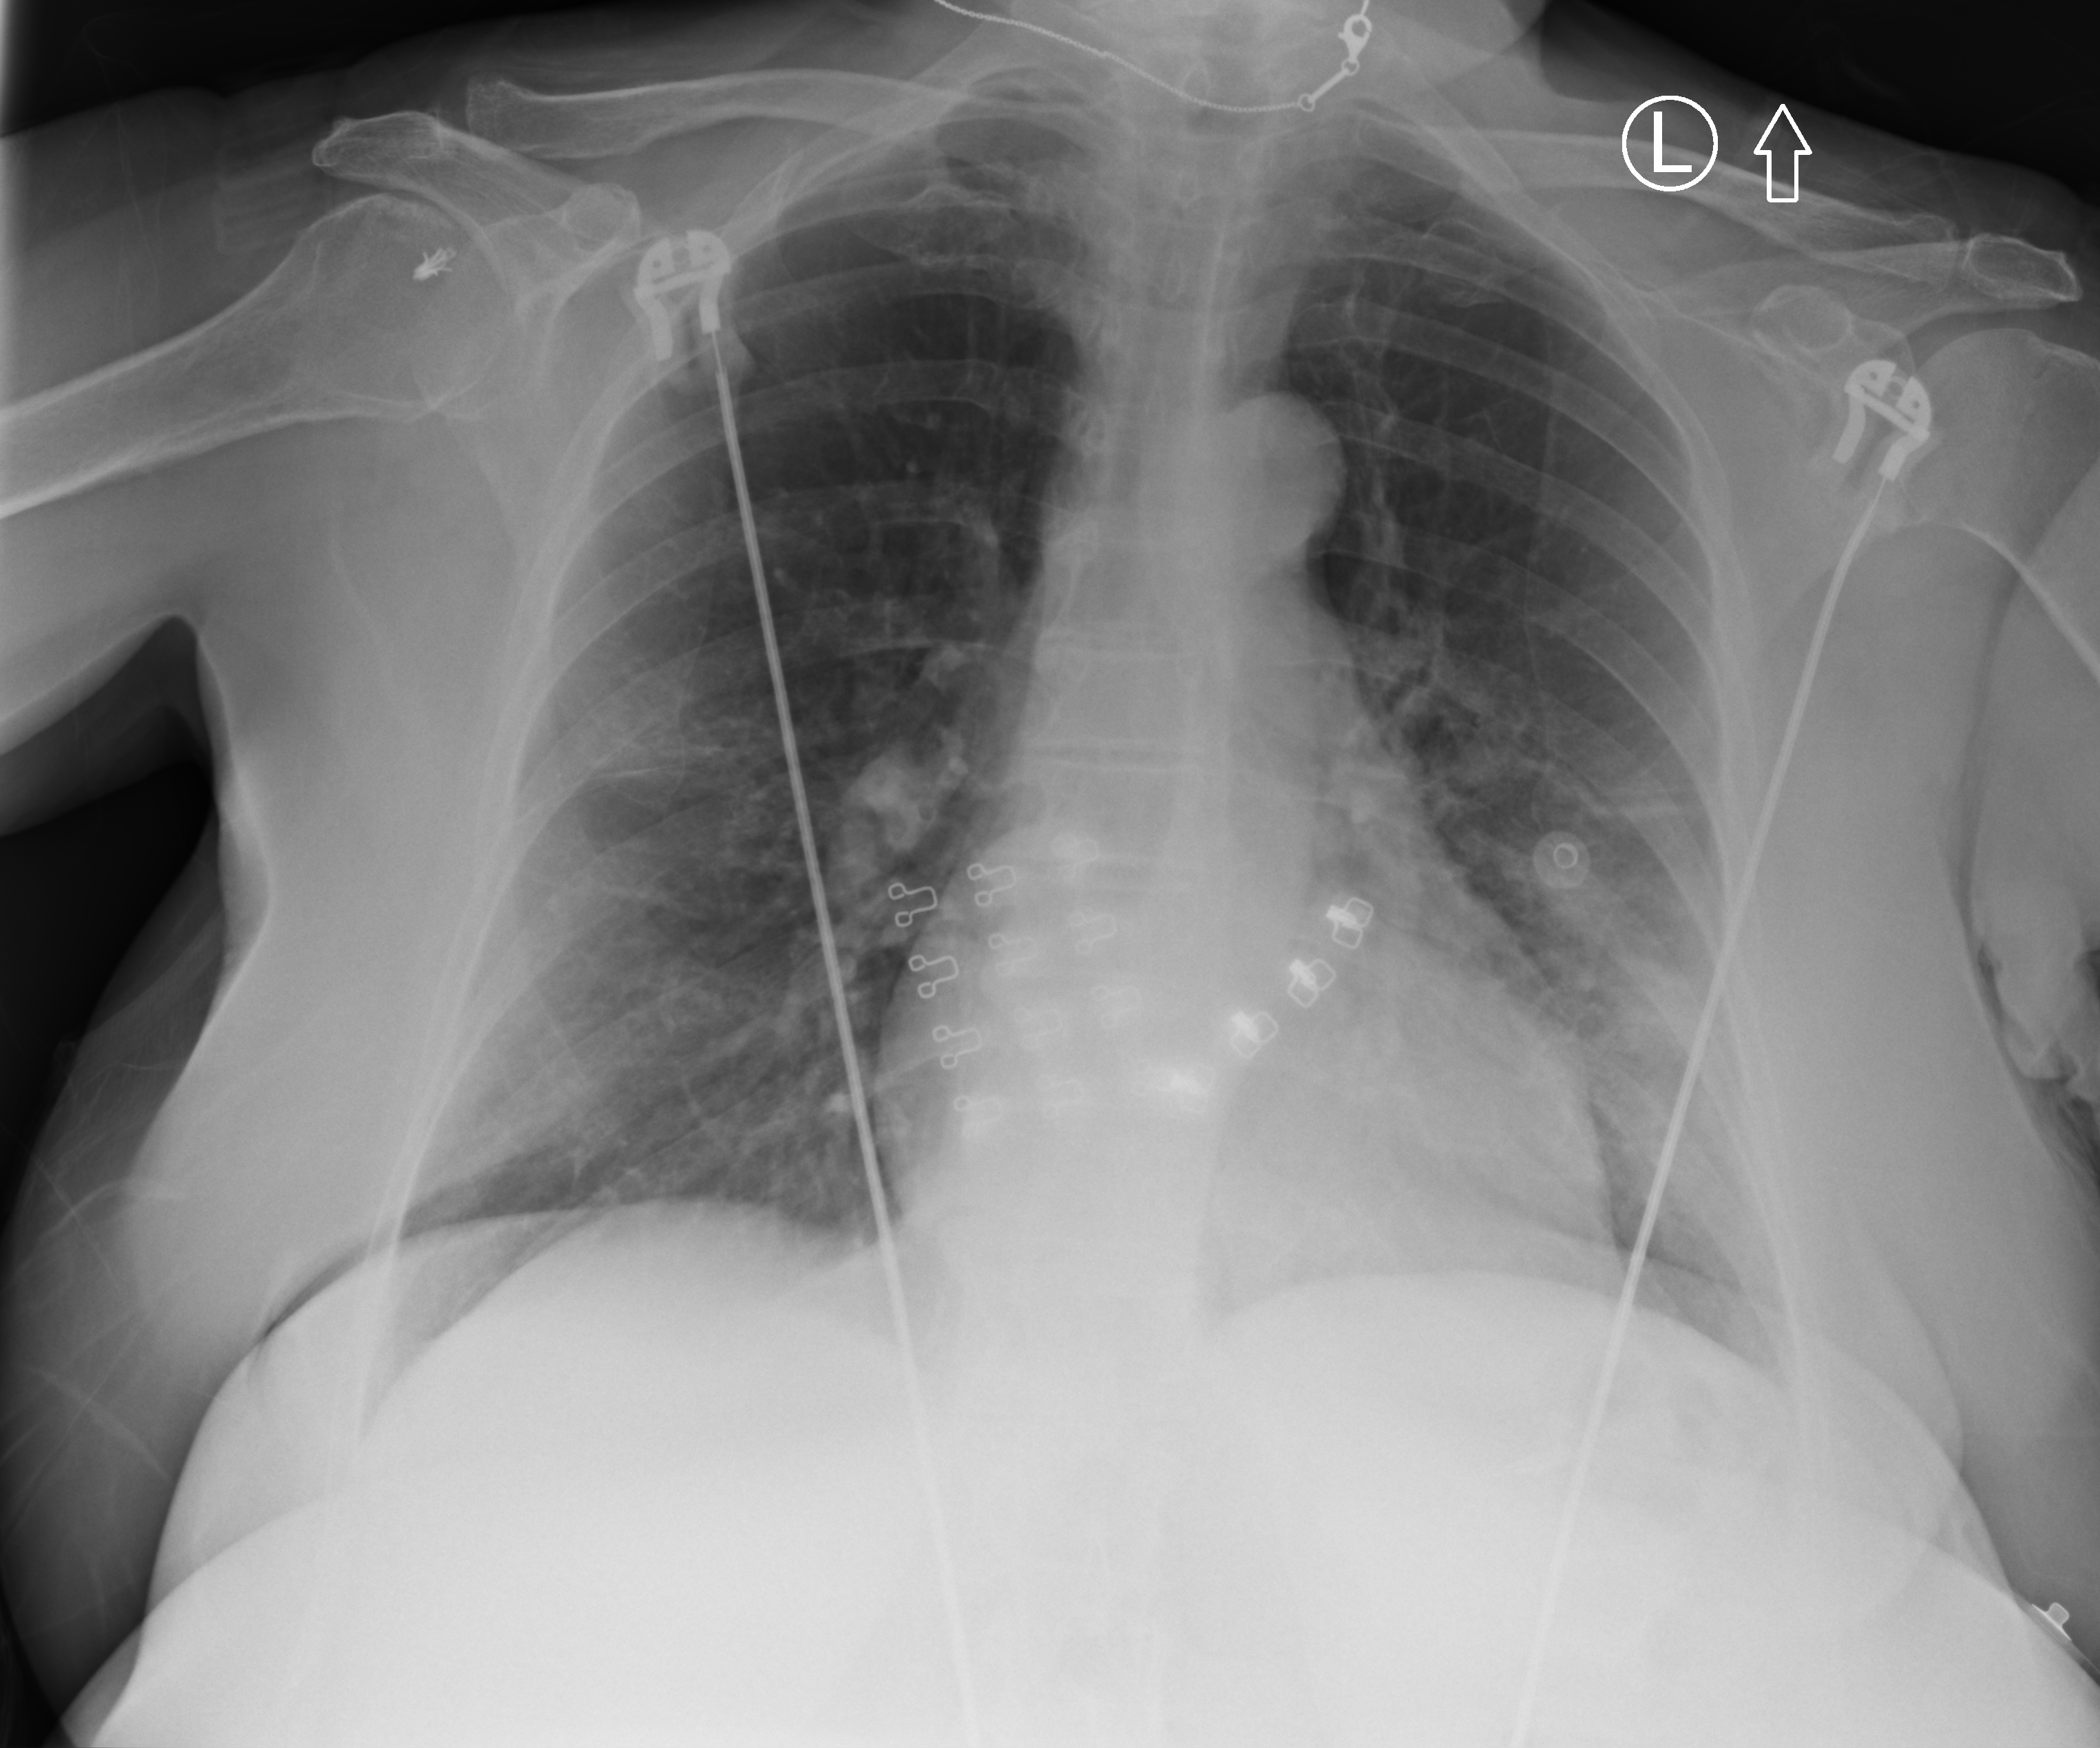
Frontal chest film.
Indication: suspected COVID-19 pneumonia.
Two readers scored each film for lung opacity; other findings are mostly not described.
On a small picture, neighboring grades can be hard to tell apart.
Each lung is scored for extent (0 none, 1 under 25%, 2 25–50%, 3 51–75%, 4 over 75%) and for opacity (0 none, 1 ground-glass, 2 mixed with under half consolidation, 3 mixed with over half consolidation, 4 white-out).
{"reads": [{"right_extent": 2, "right_opacity": 2, "left_extent": 2, "left_opacity": 3}, {"right_extent": 1, "right_opacity": 1, "left_extent": 2, "left_opacity": 2}]}